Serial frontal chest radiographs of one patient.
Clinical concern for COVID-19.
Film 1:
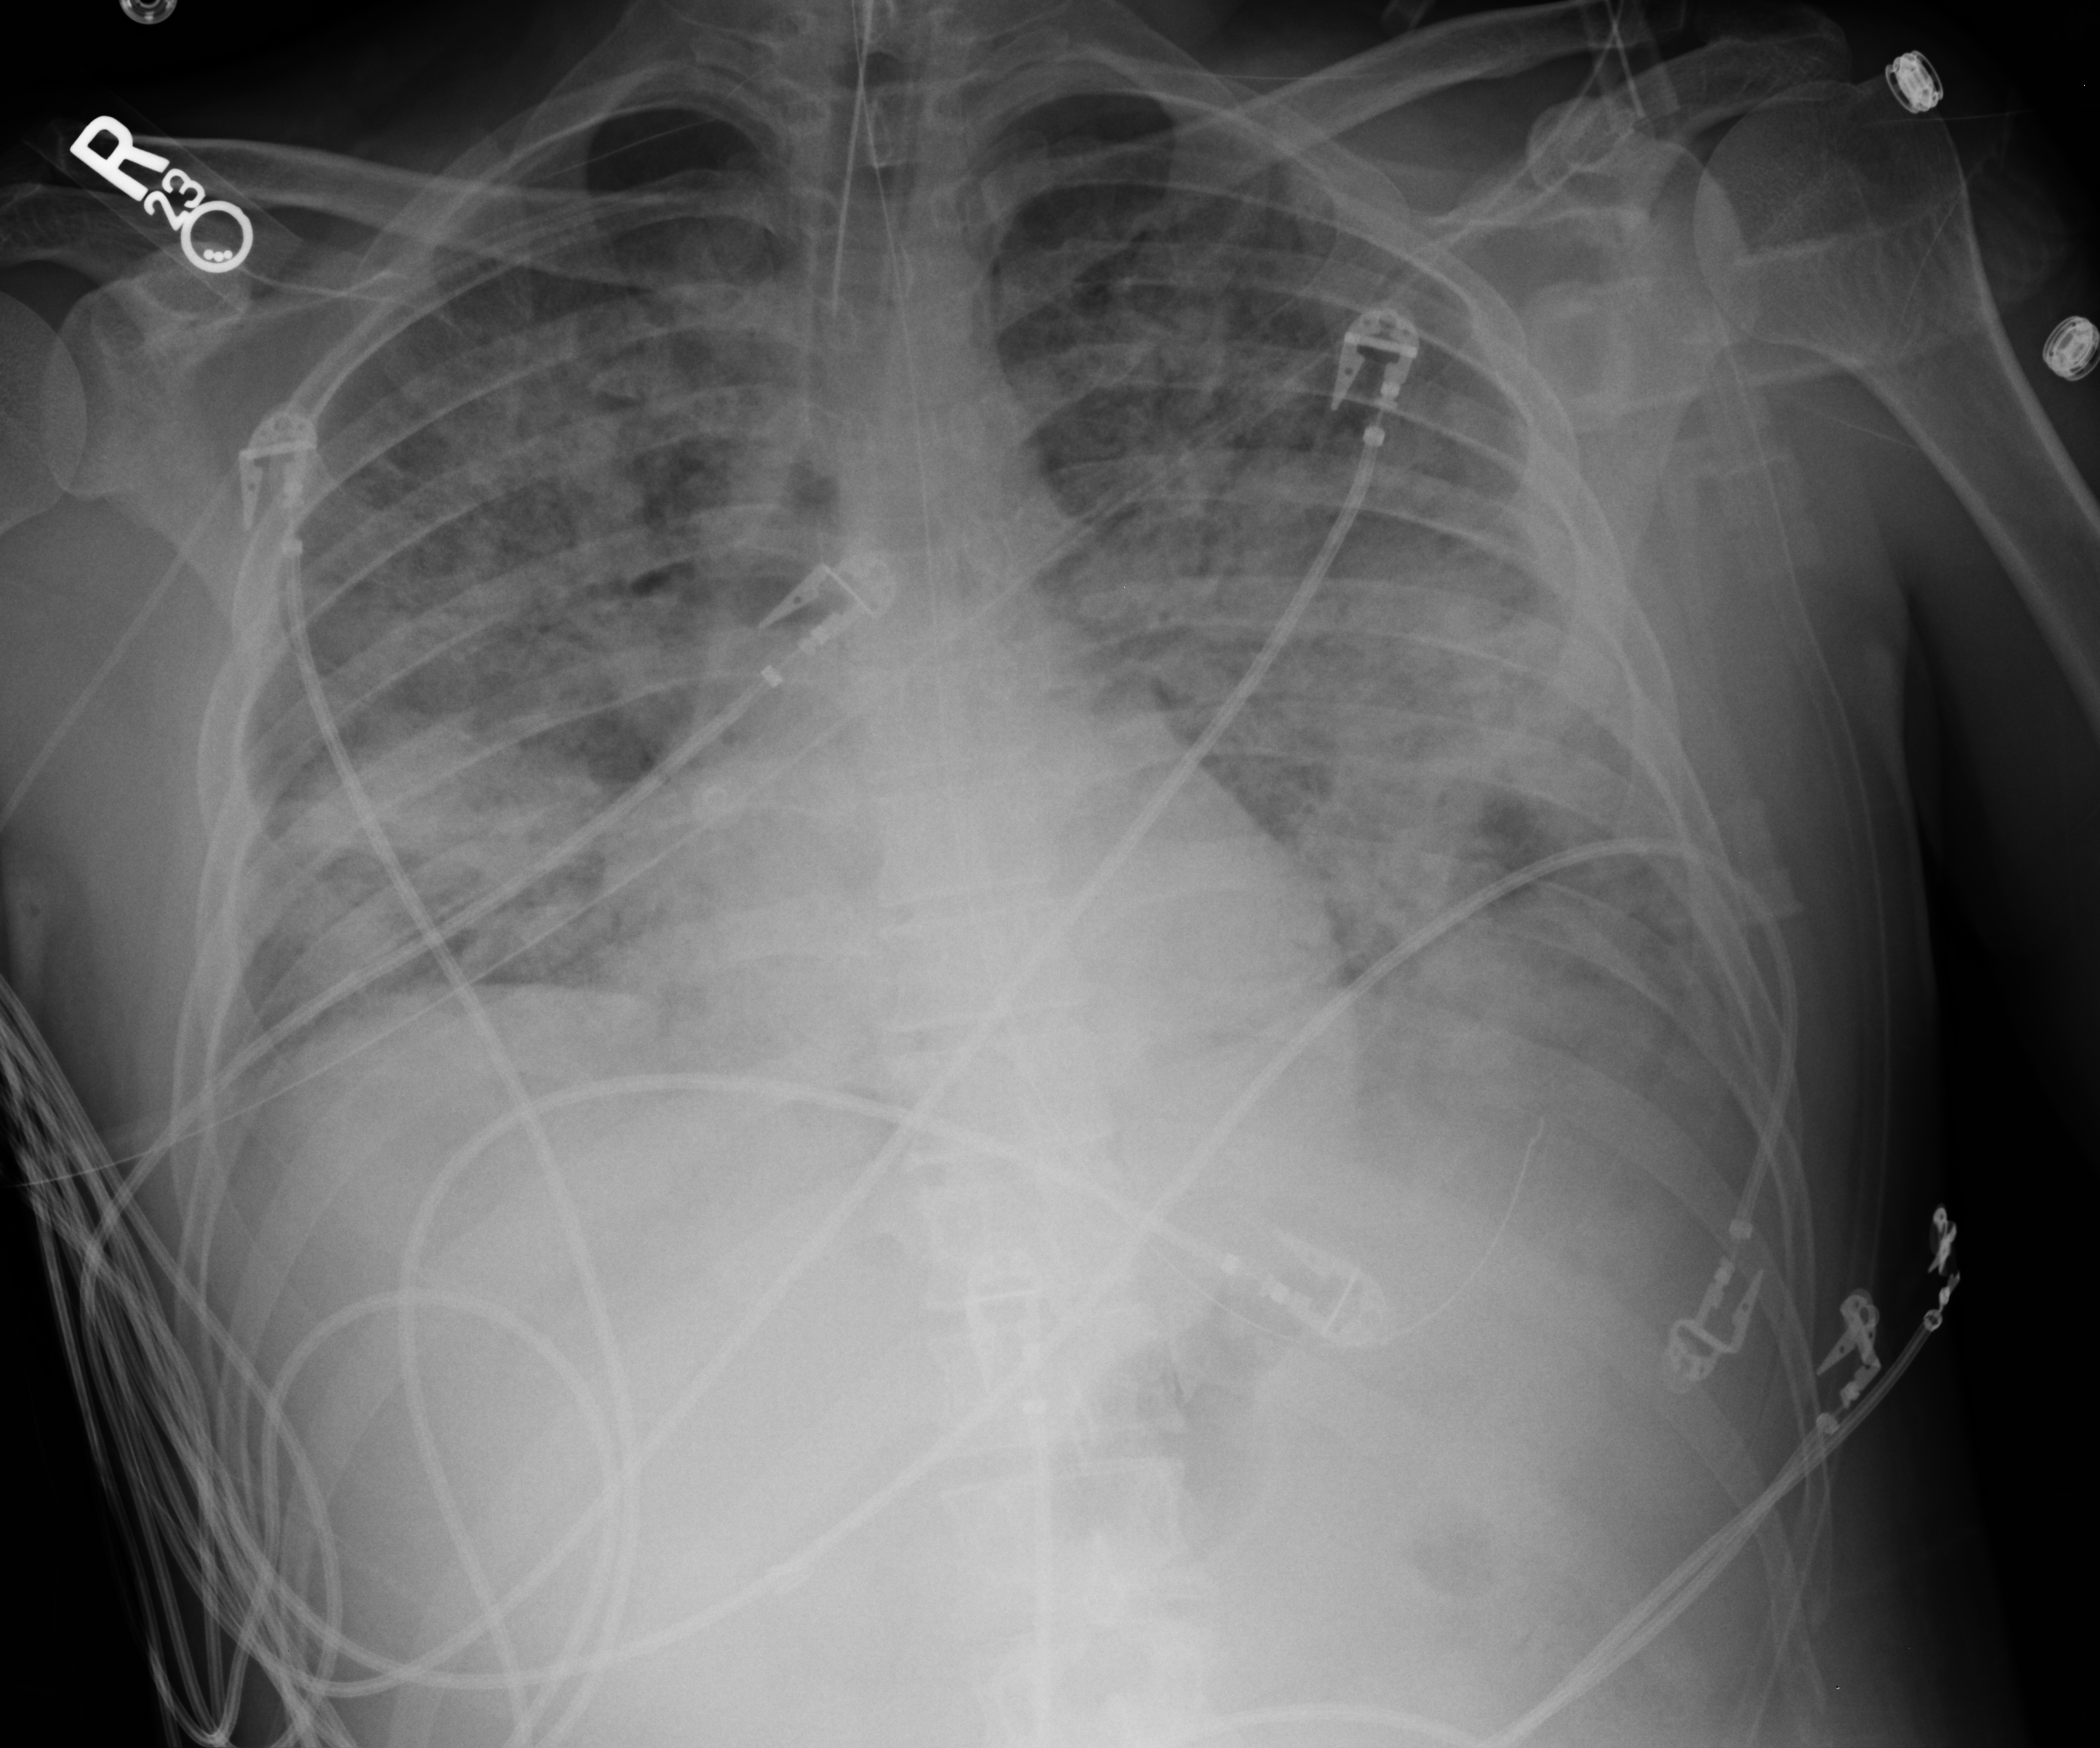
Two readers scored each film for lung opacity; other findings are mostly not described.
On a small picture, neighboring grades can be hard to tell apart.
Right lung: mixed opacity, mostly ground-glass, involving over 75%. Left lung: mixed opacity, mostly consolidation, involving over 75%.
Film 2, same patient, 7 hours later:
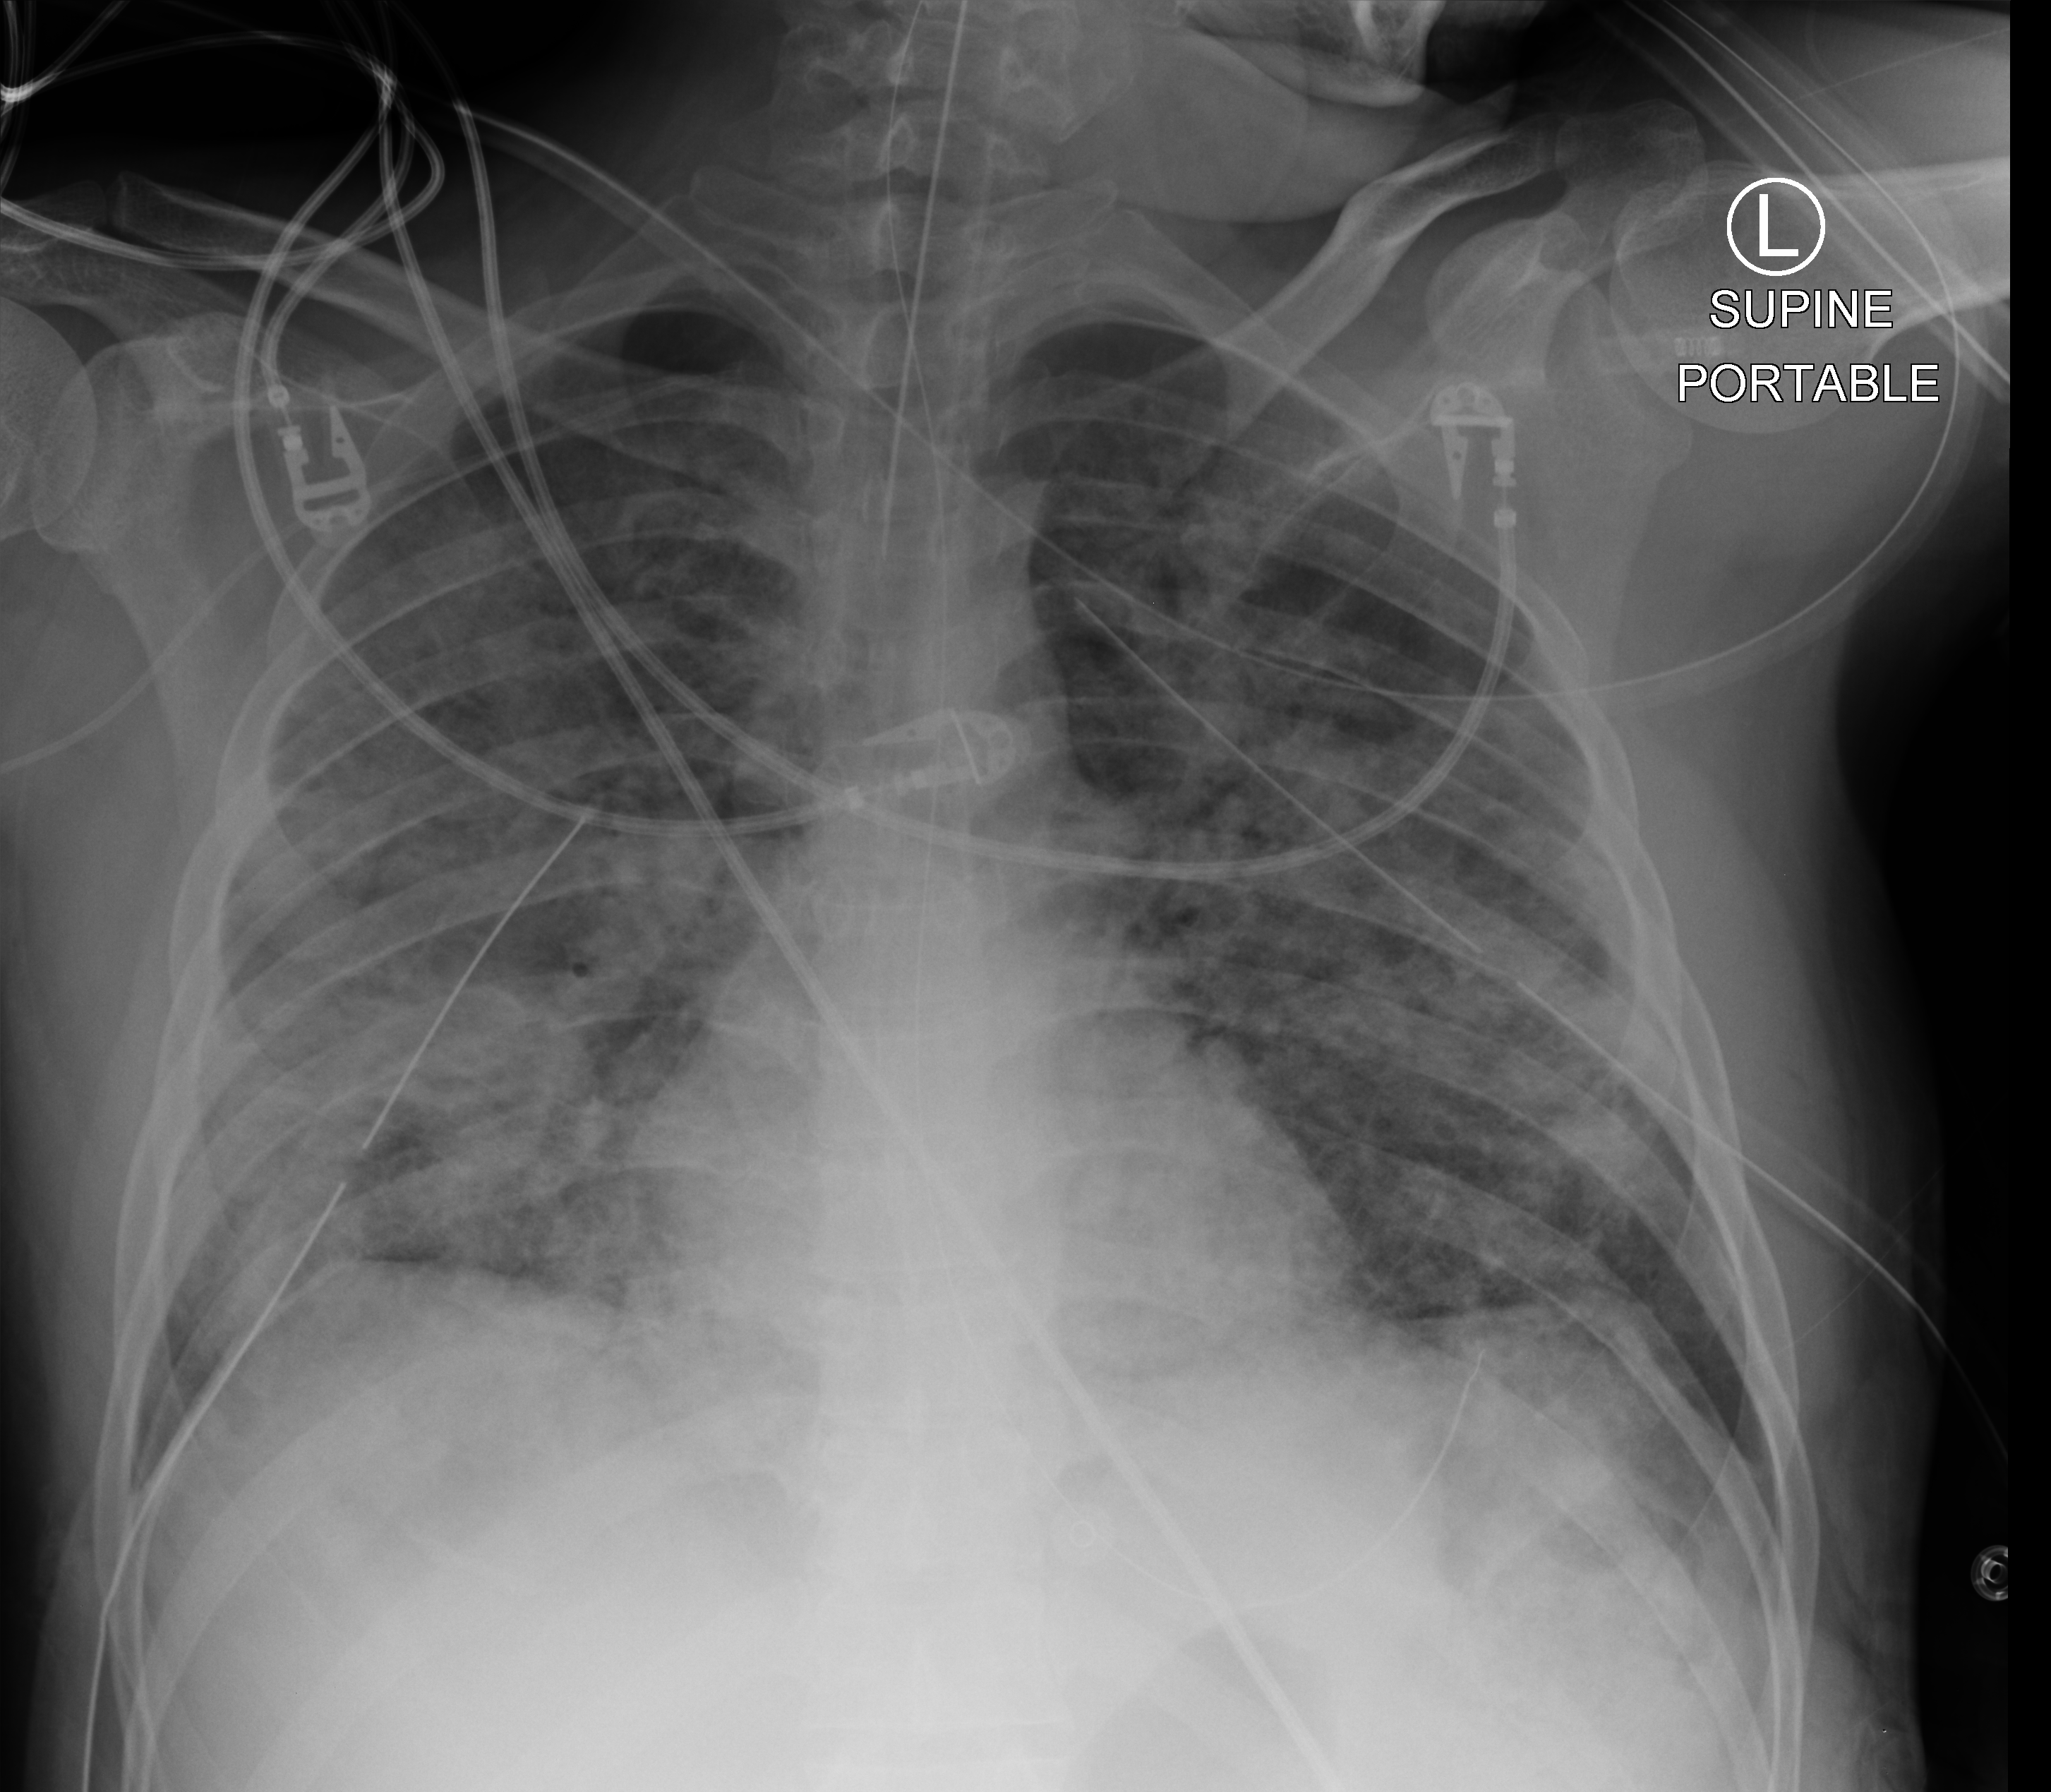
Right lung: mixed opacity, mostly consolidation, involving over 75%. Left lung: mixed opacity, mostly ground-glass, involving 51–100% (readers differ).
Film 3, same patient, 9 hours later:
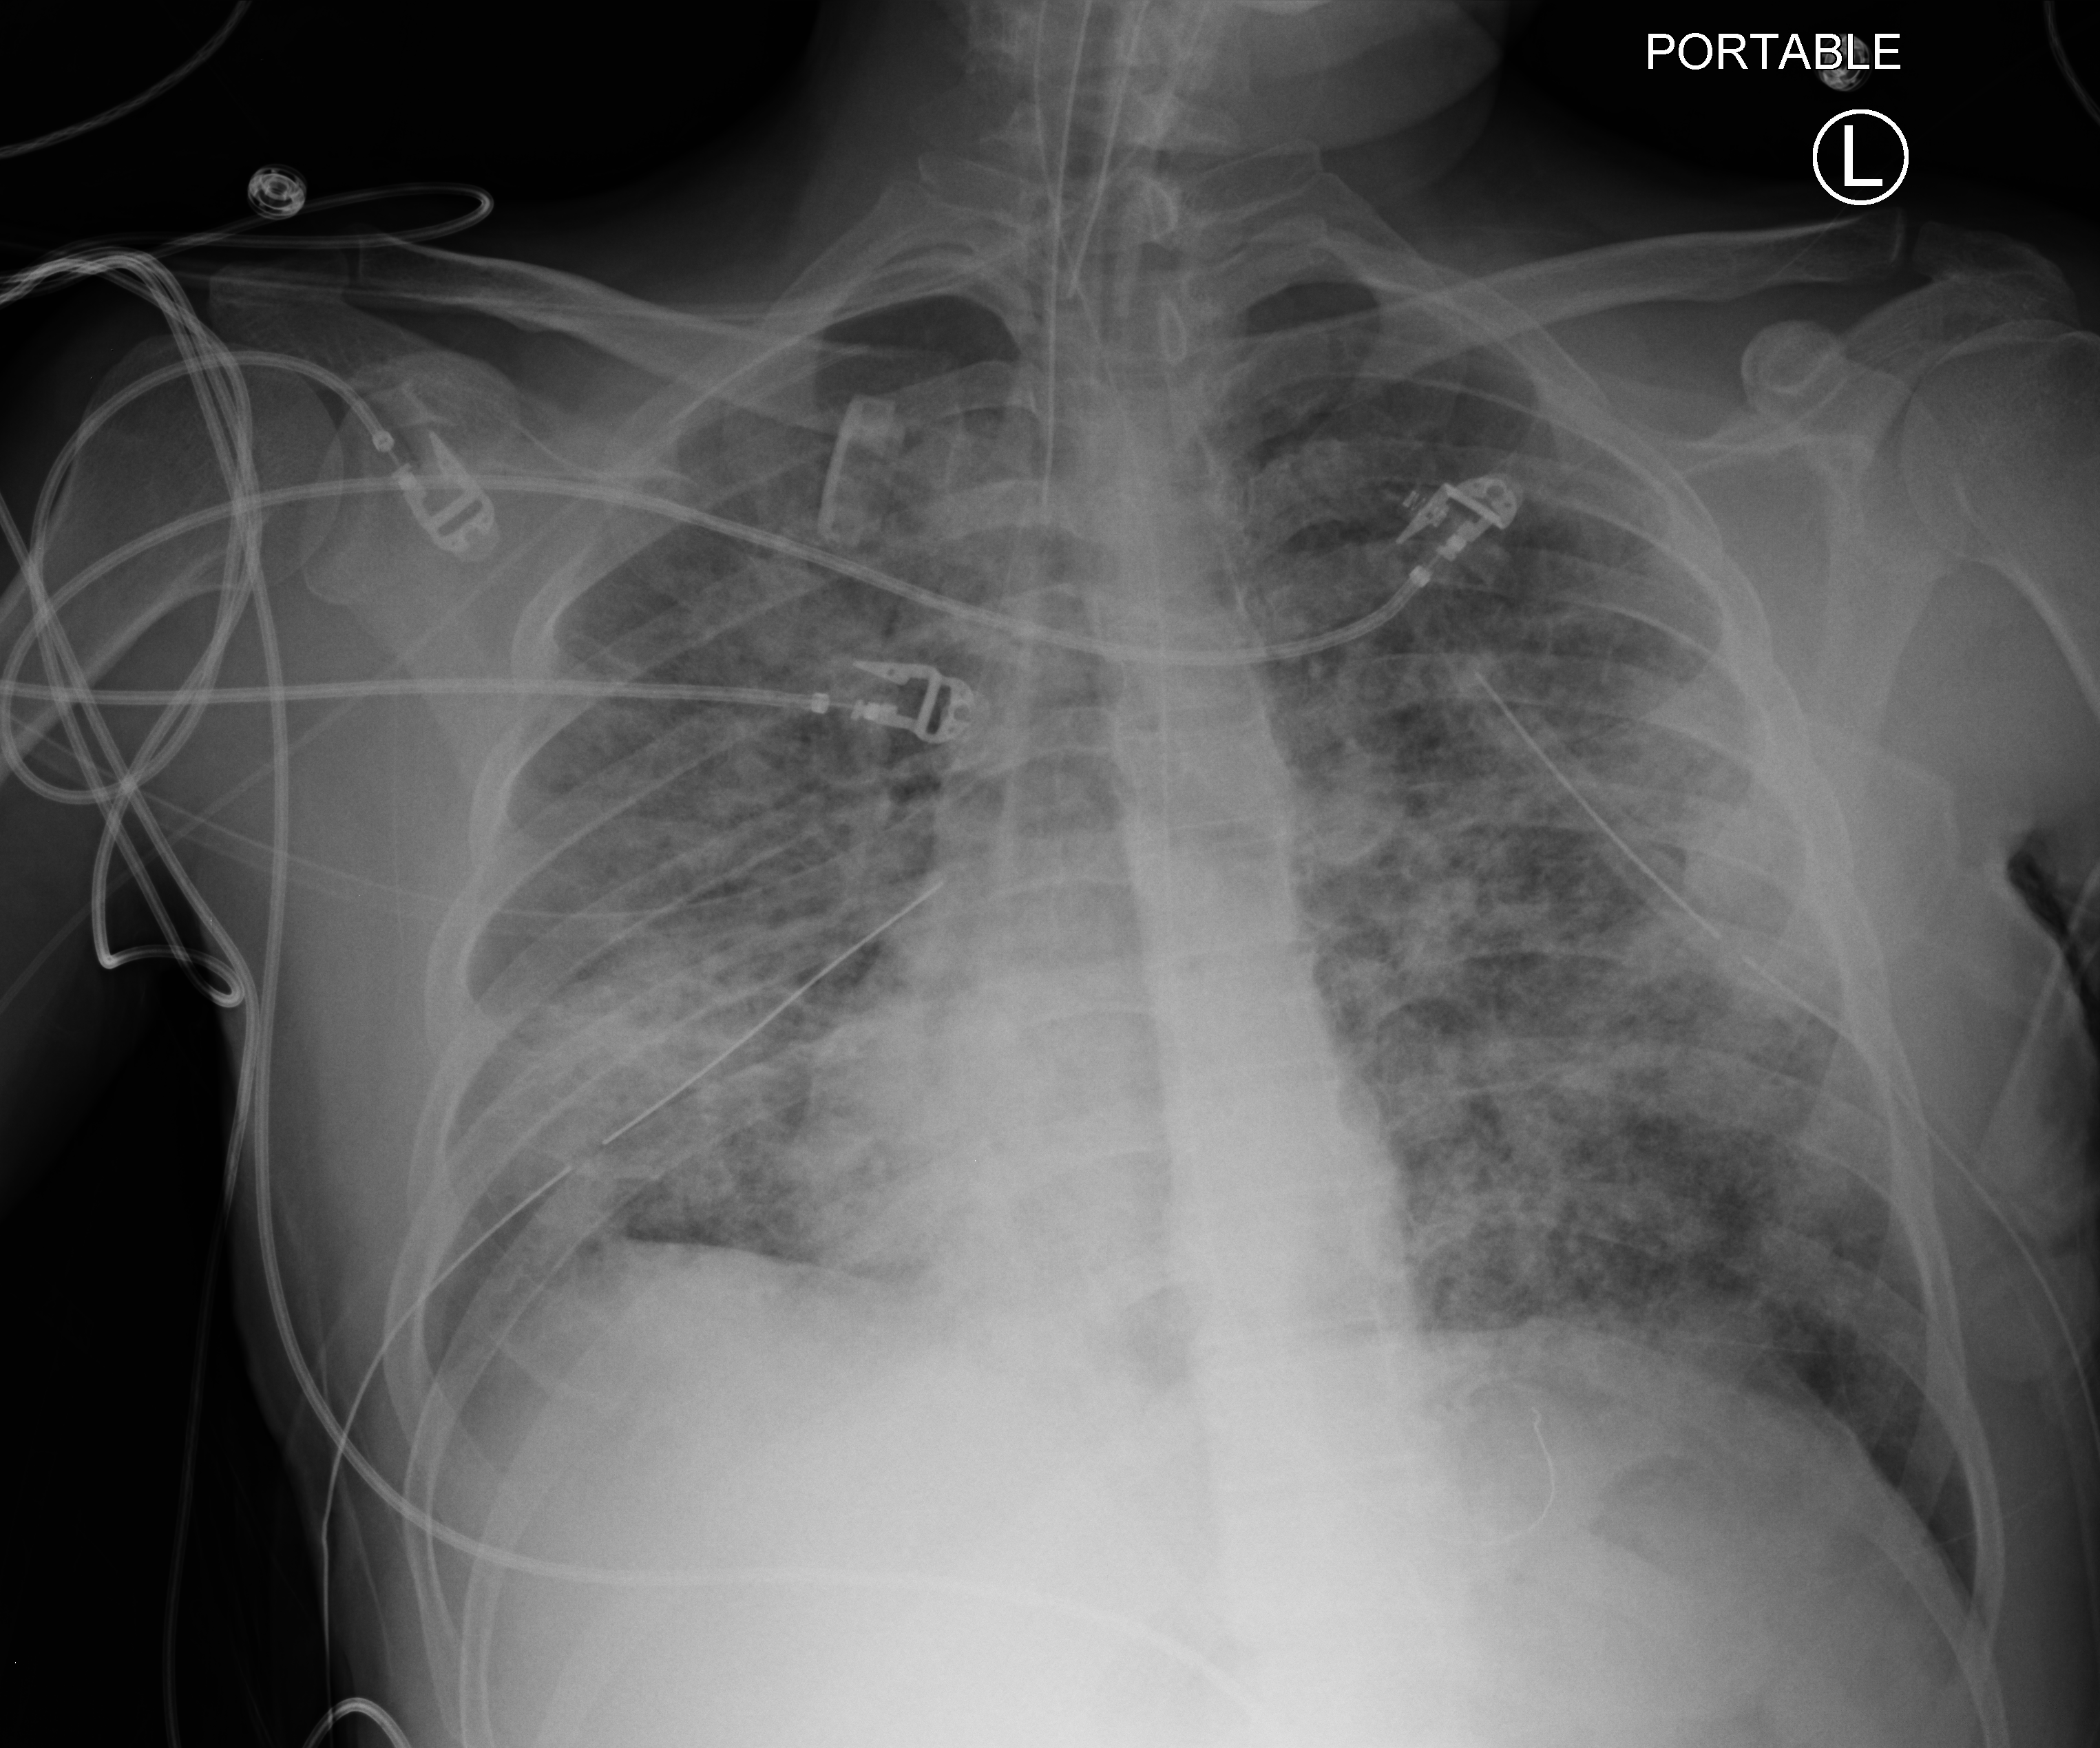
Right lung: one reader saw mixed opacity, mostly ground-glass, involving over 75%; the other saw ground-glass opacity, involving over 75%. Left lung: one reader saw mixed opacity, mostly ground-glass, involving over 75%; the other saw ground-glass opacity, involving over 75%.
The first and last films have the same mean total extent, 8 of 8.